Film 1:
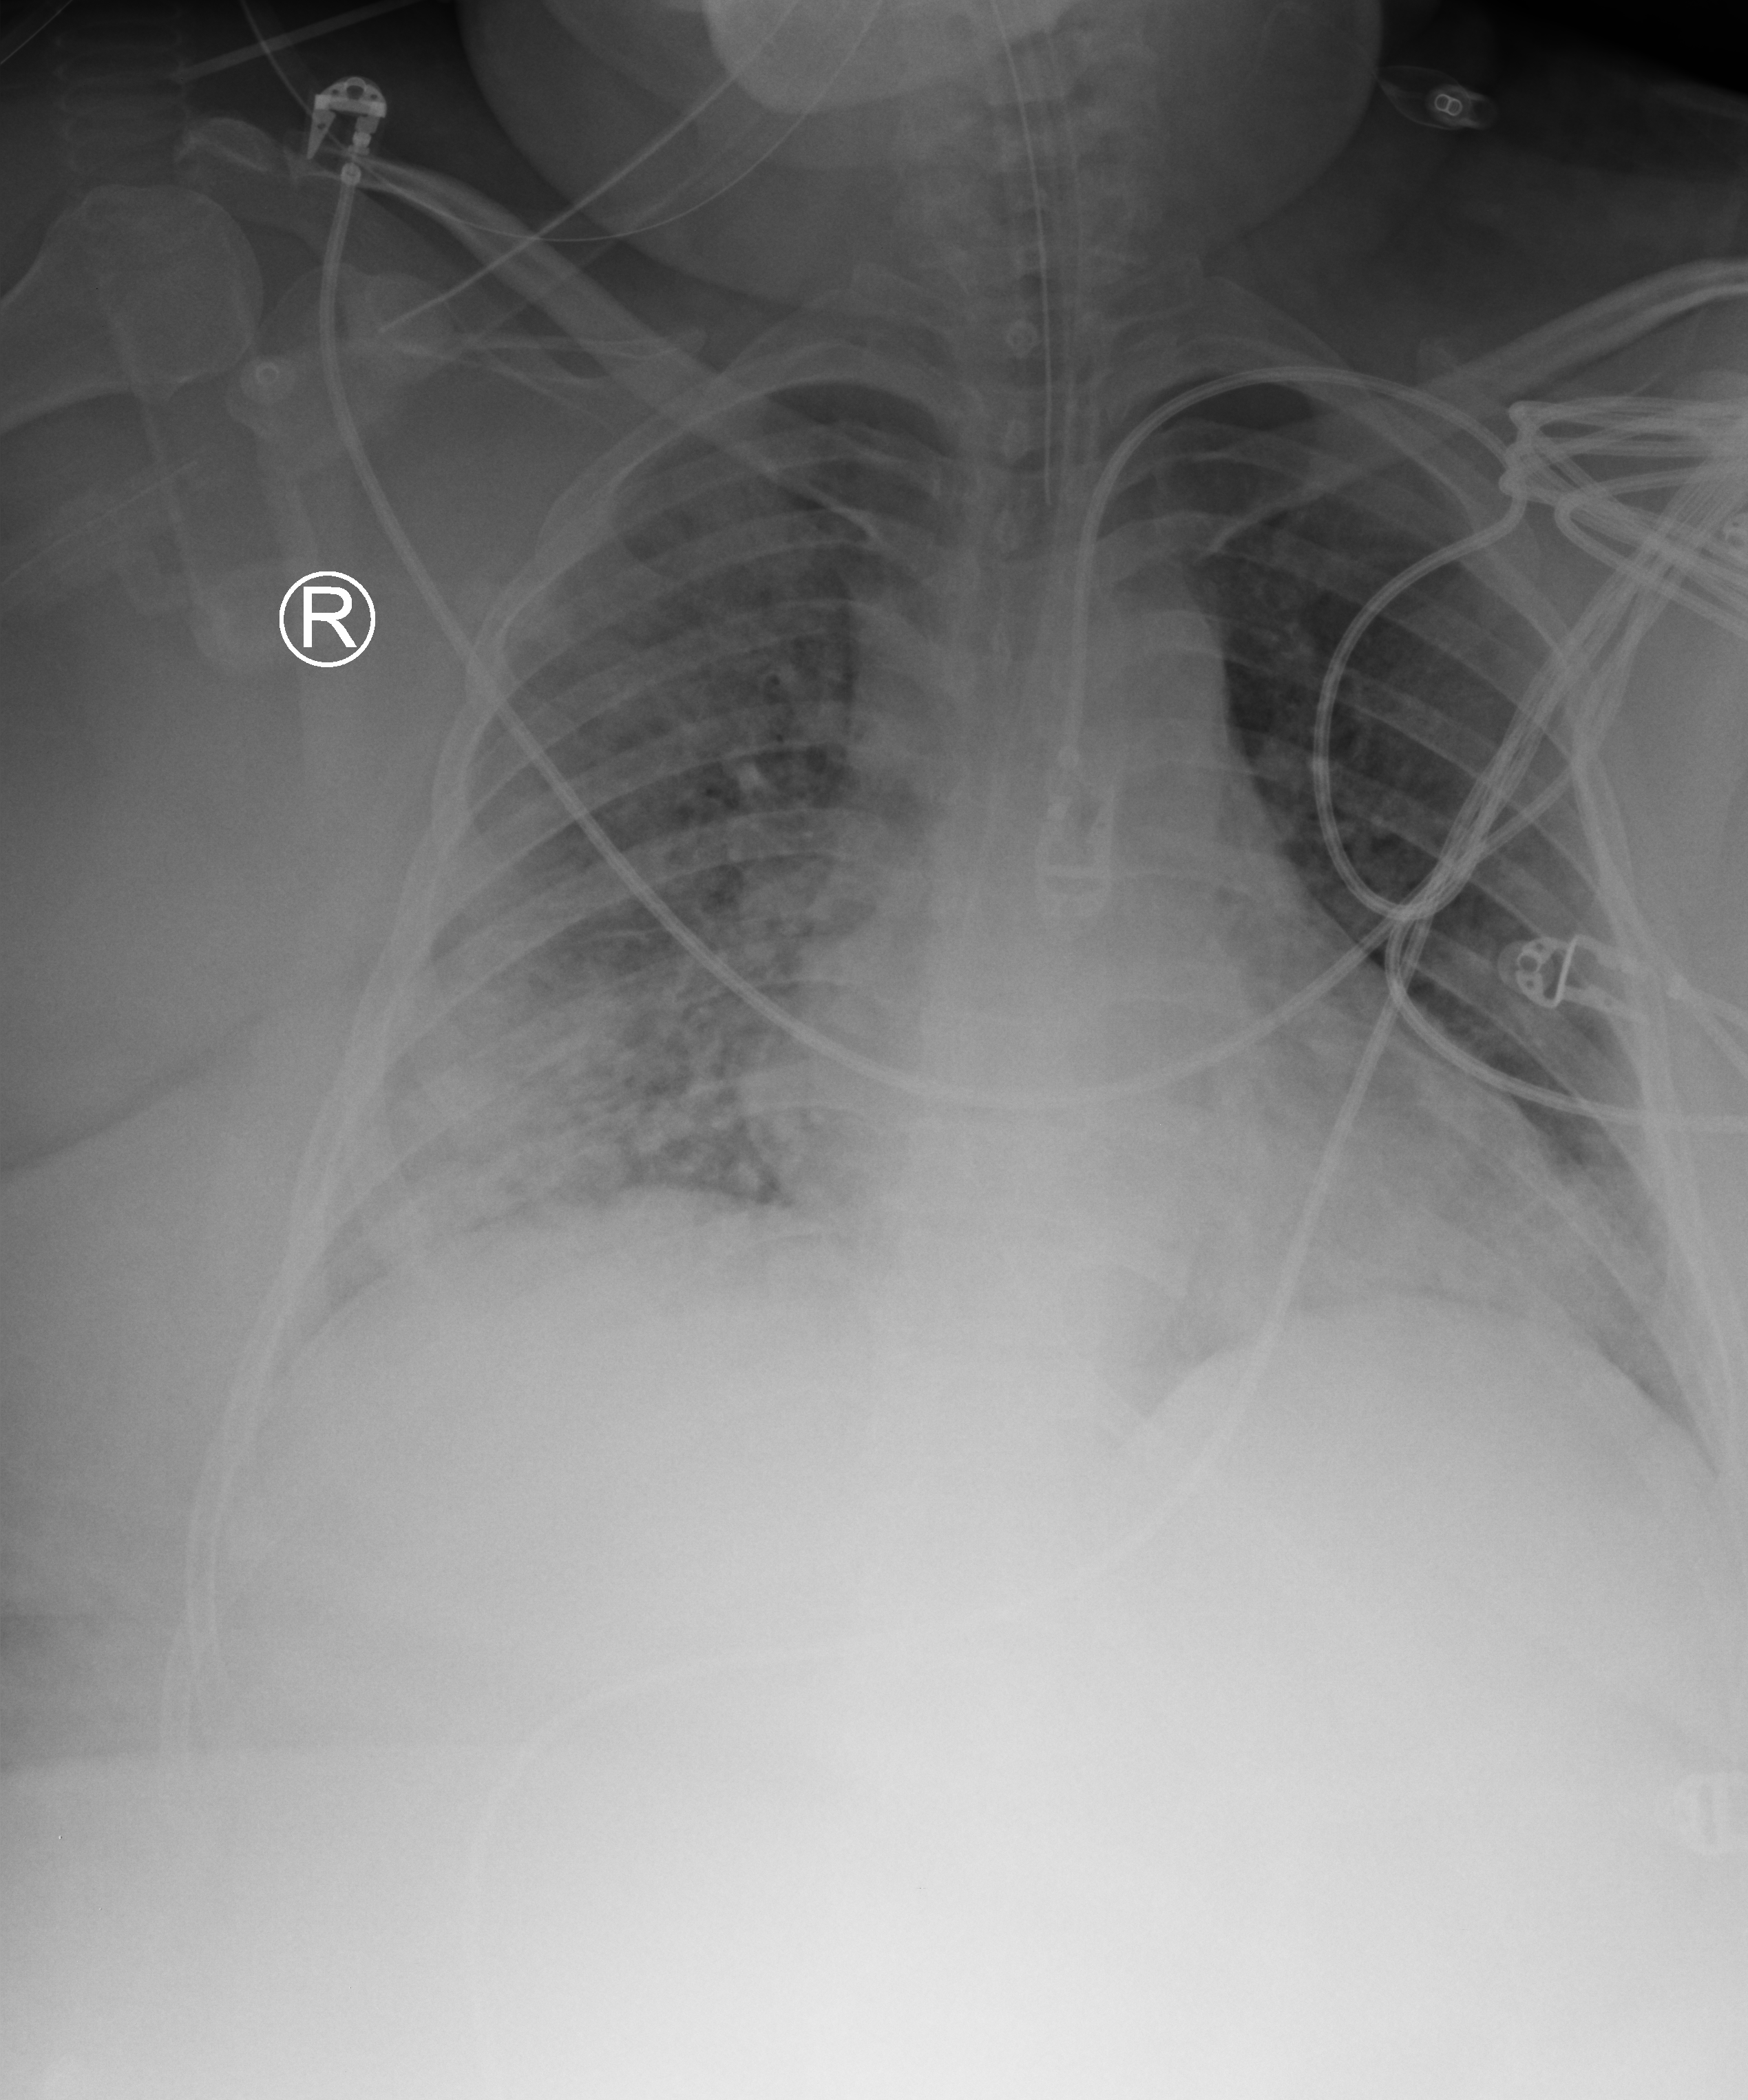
Frontal chest radiograph.
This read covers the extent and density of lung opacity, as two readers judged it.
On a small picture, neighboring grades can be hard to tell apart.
Right lung: mixed opacity, mostly consolidation, involving over 75%. Left lung: one reader saw ground-glass opacity, involving under 25%; the other saw mixed opacity, mostly ground-glass, involving 25–50%.
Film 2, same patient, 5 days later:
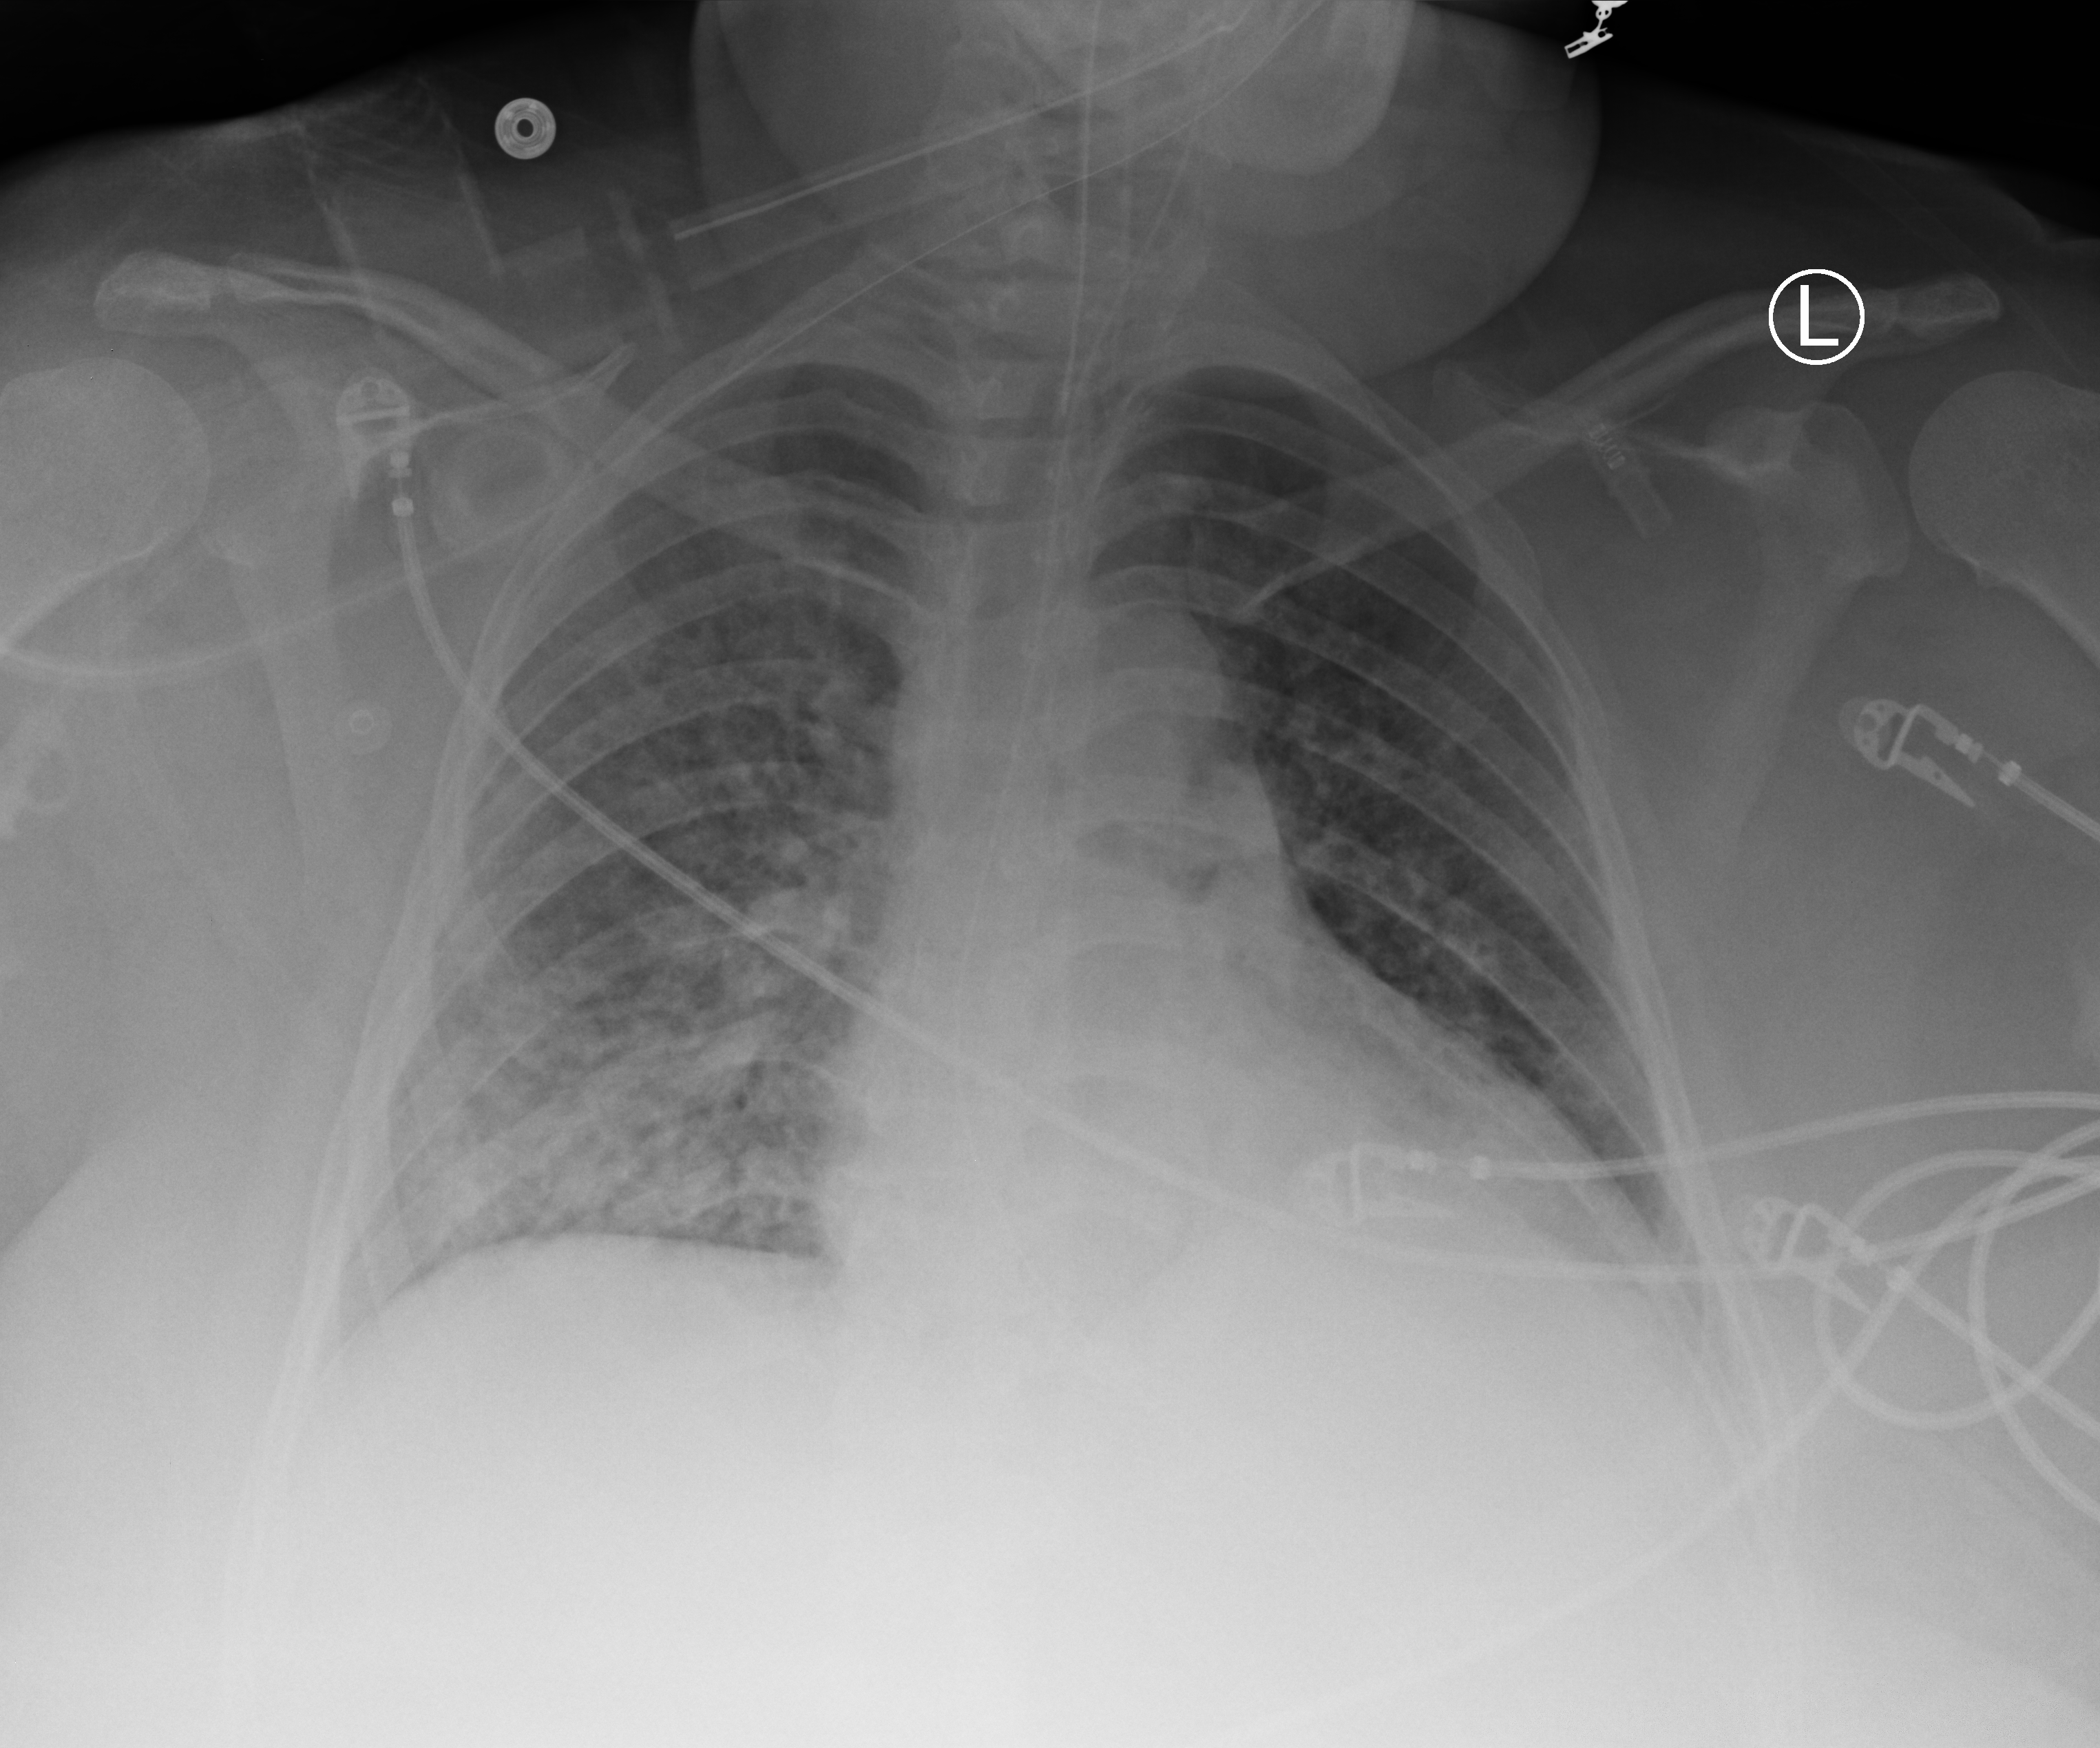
Right lung: one reader saw mixed opacity, mostly consolidation, involving 51–75%; the other saw mixed opacity, mostly ground-glass, involving over 75%. Left lung: one reader saw ground-glass opacity, involving under 25%; the other saw mixed opacity, mostly ground-glass, involving 25–50%.
Mean total extent fell from 5.5 of 8 on the first film to 5 on the last.